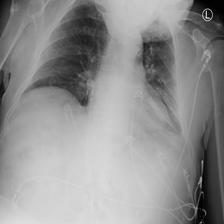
Chest X-ray, frontal view.
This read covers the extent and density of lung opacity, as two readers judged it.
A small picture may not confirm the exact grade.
Right lung: clear. Left lung: clear to one reader; ground-glass opacity involving under 25% to the other.